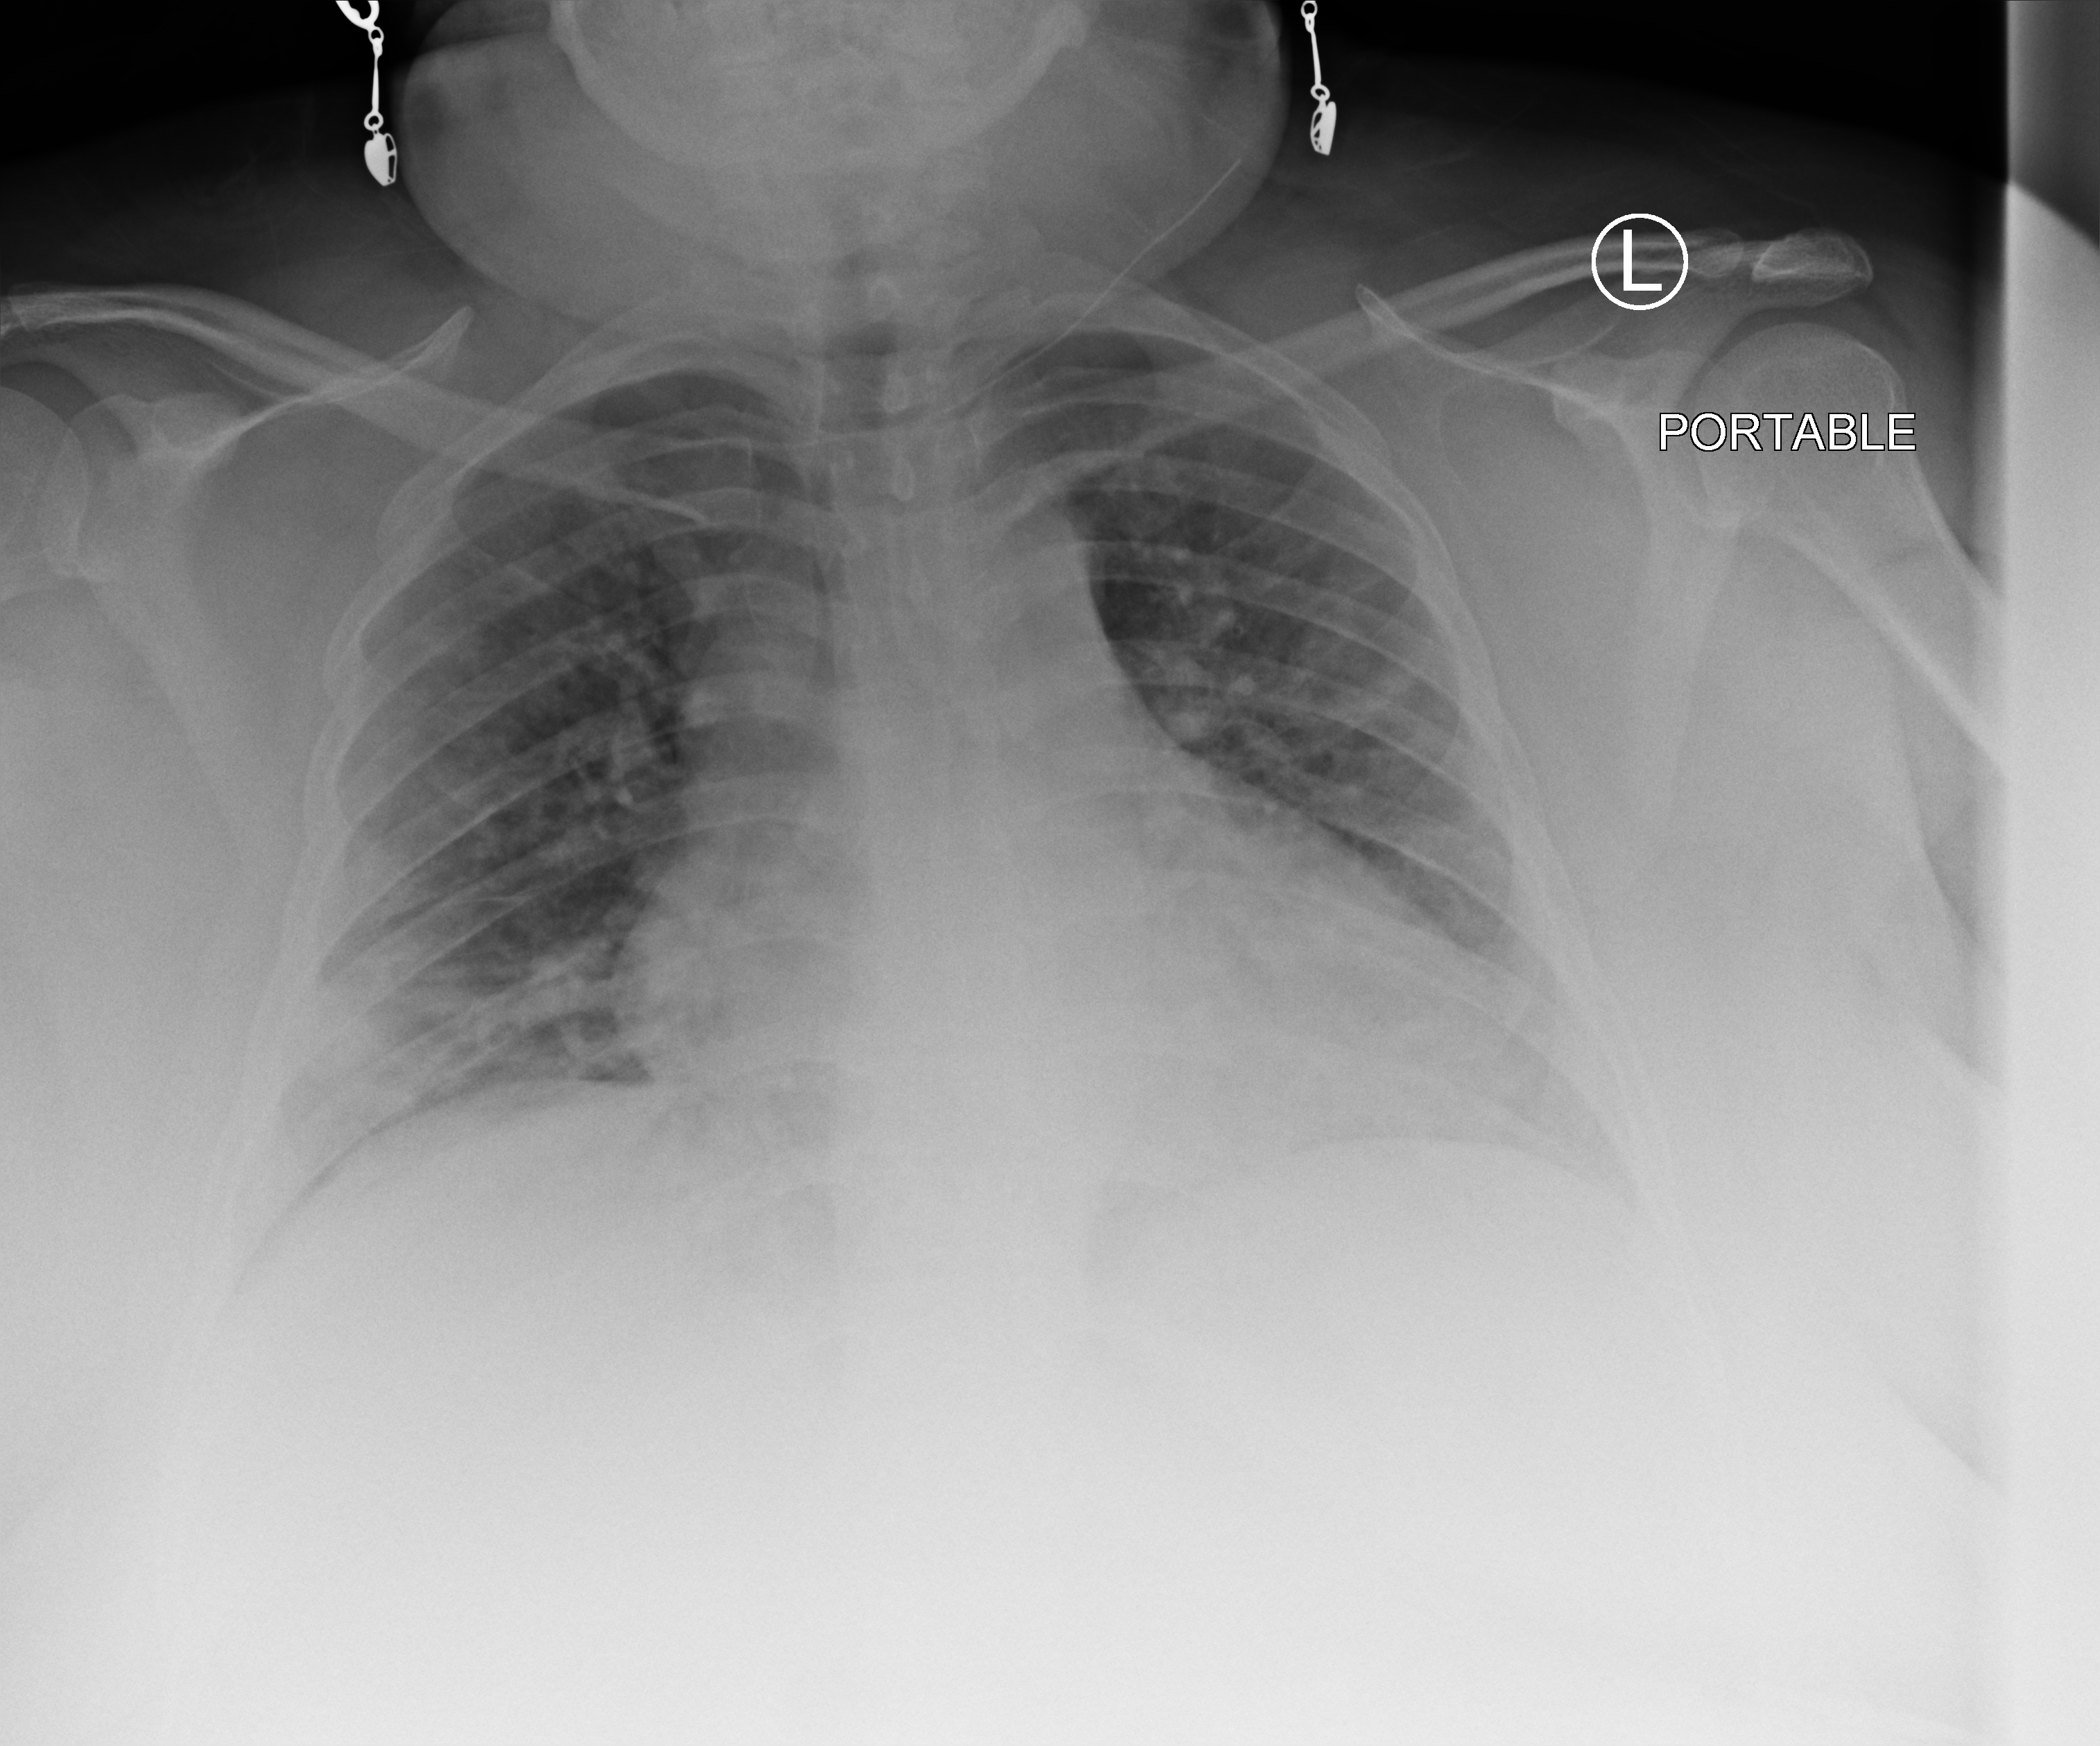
Frontal chest film.
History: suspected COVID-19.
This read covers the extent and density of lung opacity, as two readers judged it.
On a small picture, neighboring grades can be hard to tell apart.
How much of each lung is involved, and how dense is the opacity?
Right lung: ground-glass opacity, involving under 25%. Left lung: ground-glass opacity, involving under 25%.